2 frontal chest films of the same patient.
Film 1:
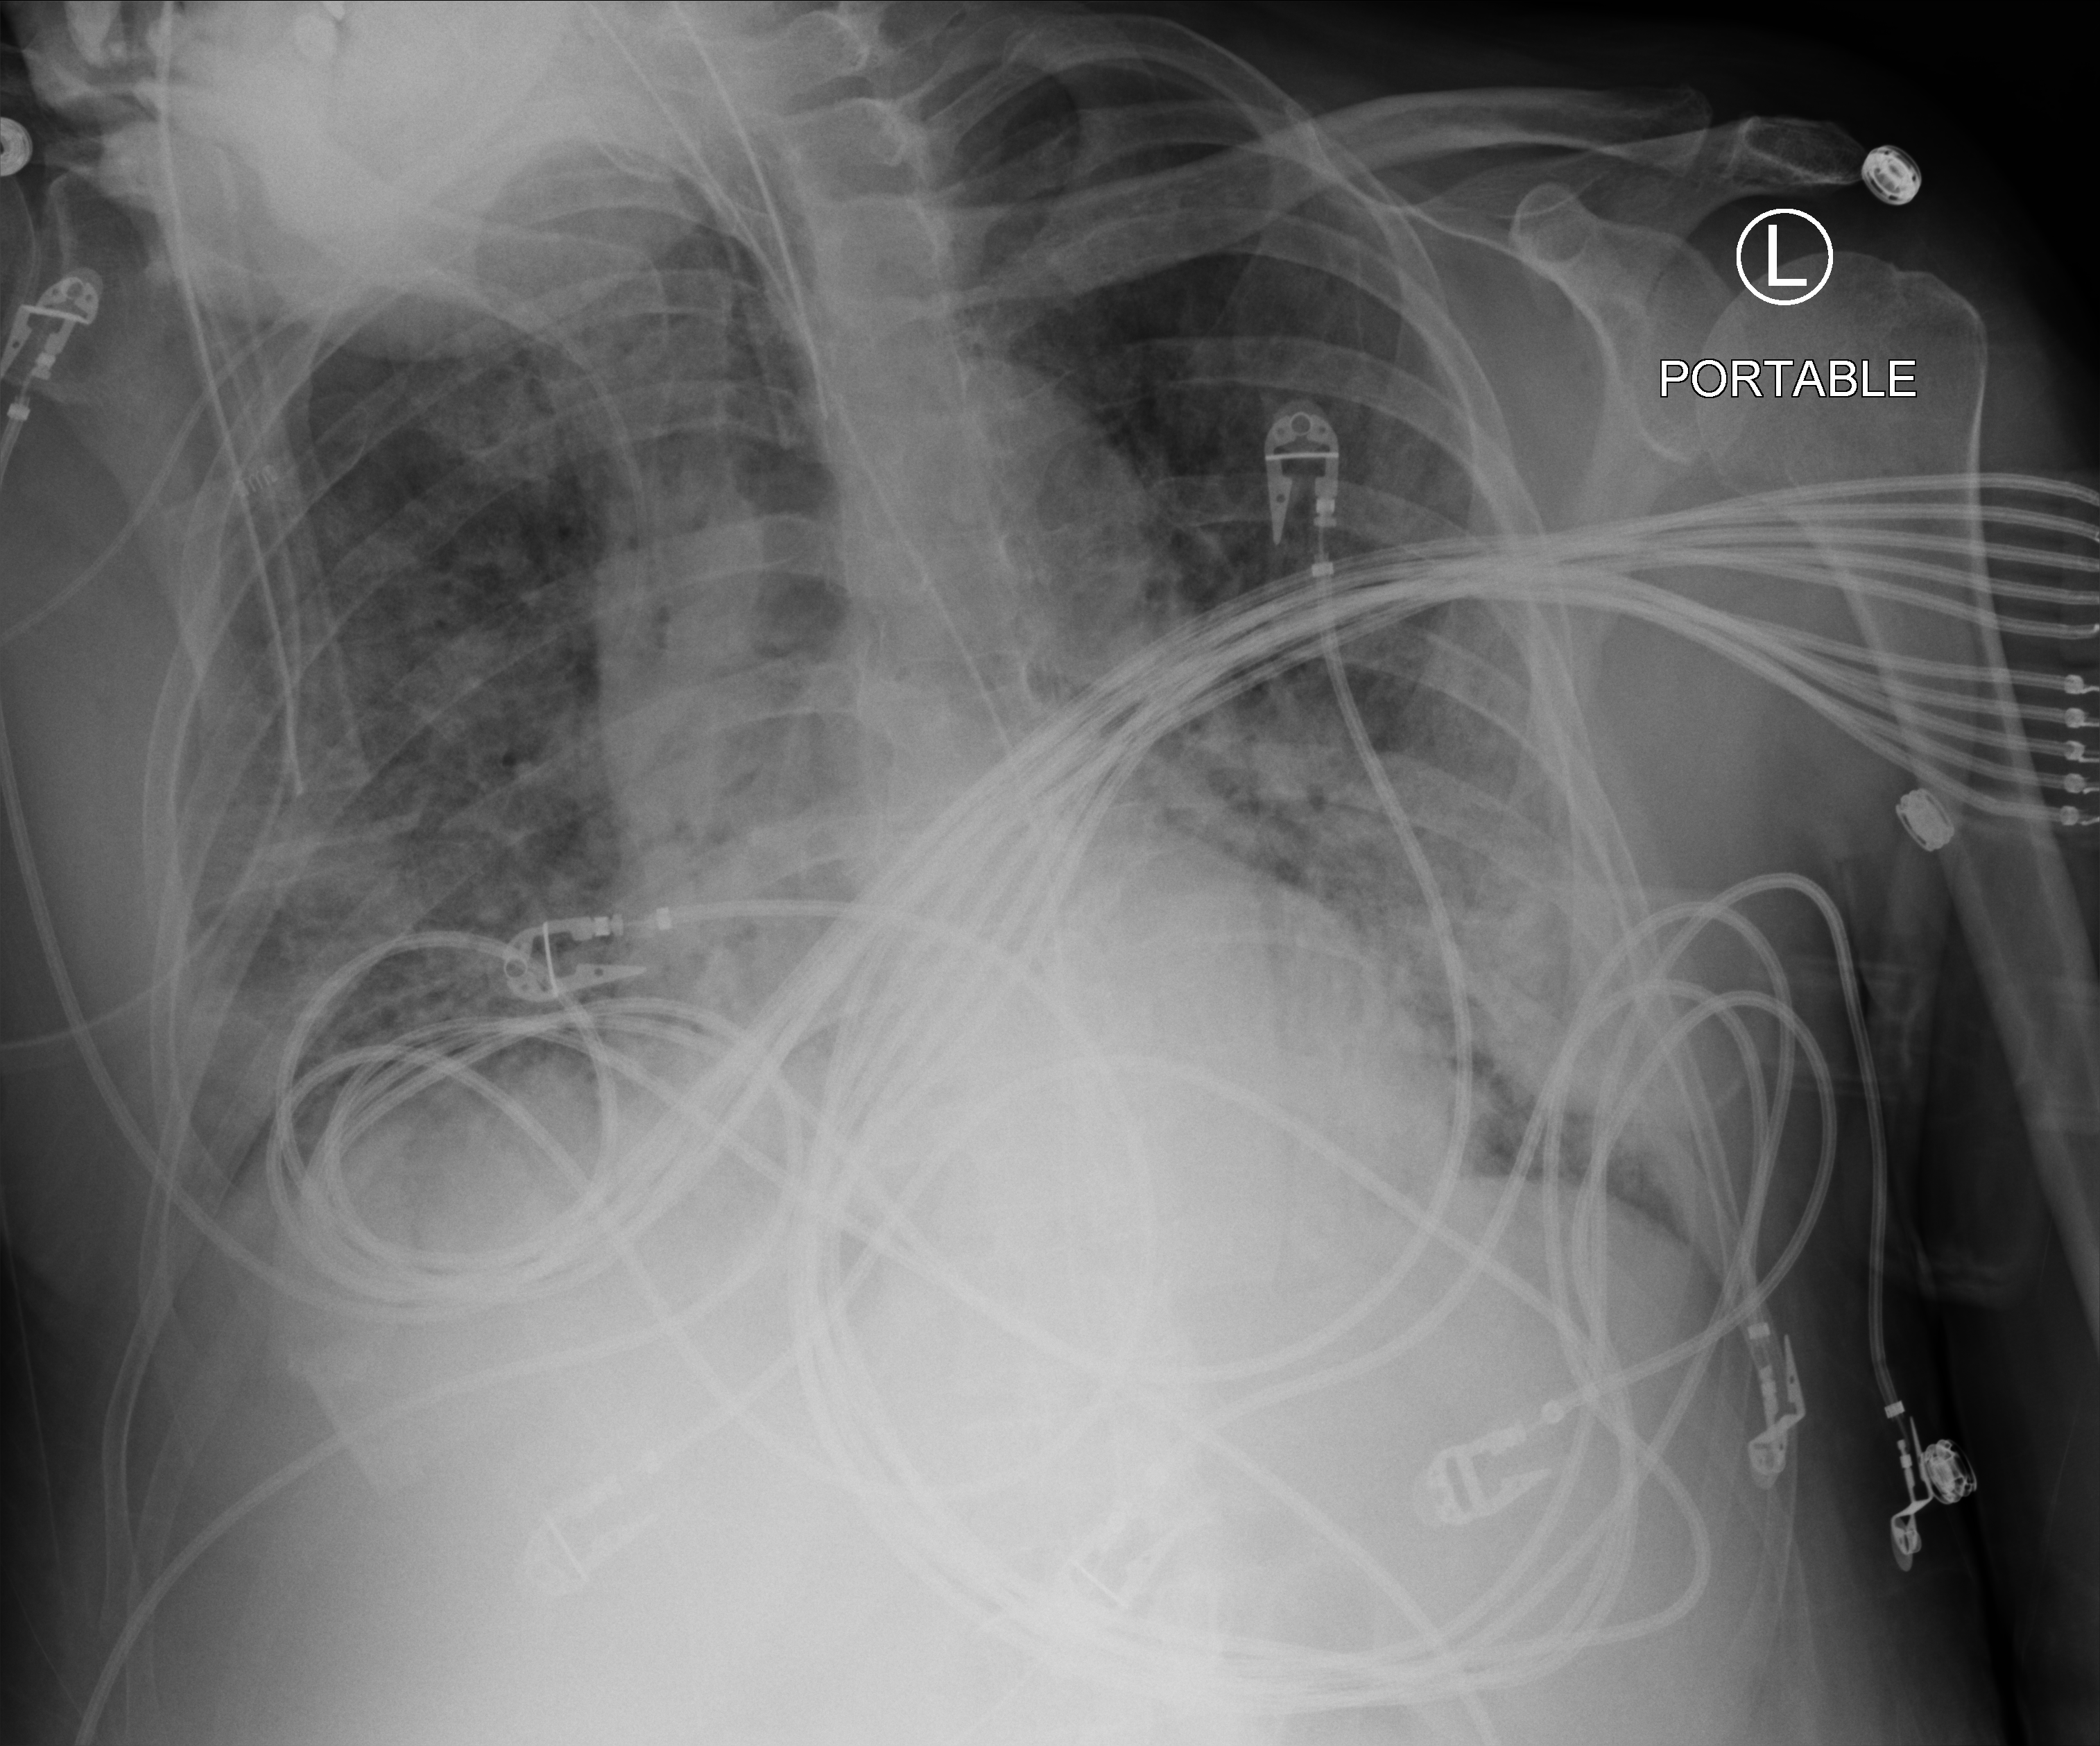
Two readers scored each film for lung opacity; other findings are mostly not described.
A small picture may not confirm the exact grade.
Right lung: one reader saw mixed opacity, mostly consolidation, involving 51–75%; the other saw mixed opacity, mostly ground-glass, involving over 75%. Left lung: one reader saw mixed opacity, mostly consolidation, involving 51–75%; the other saw mixed opacity, mostly ground-glass, involving over 75%.
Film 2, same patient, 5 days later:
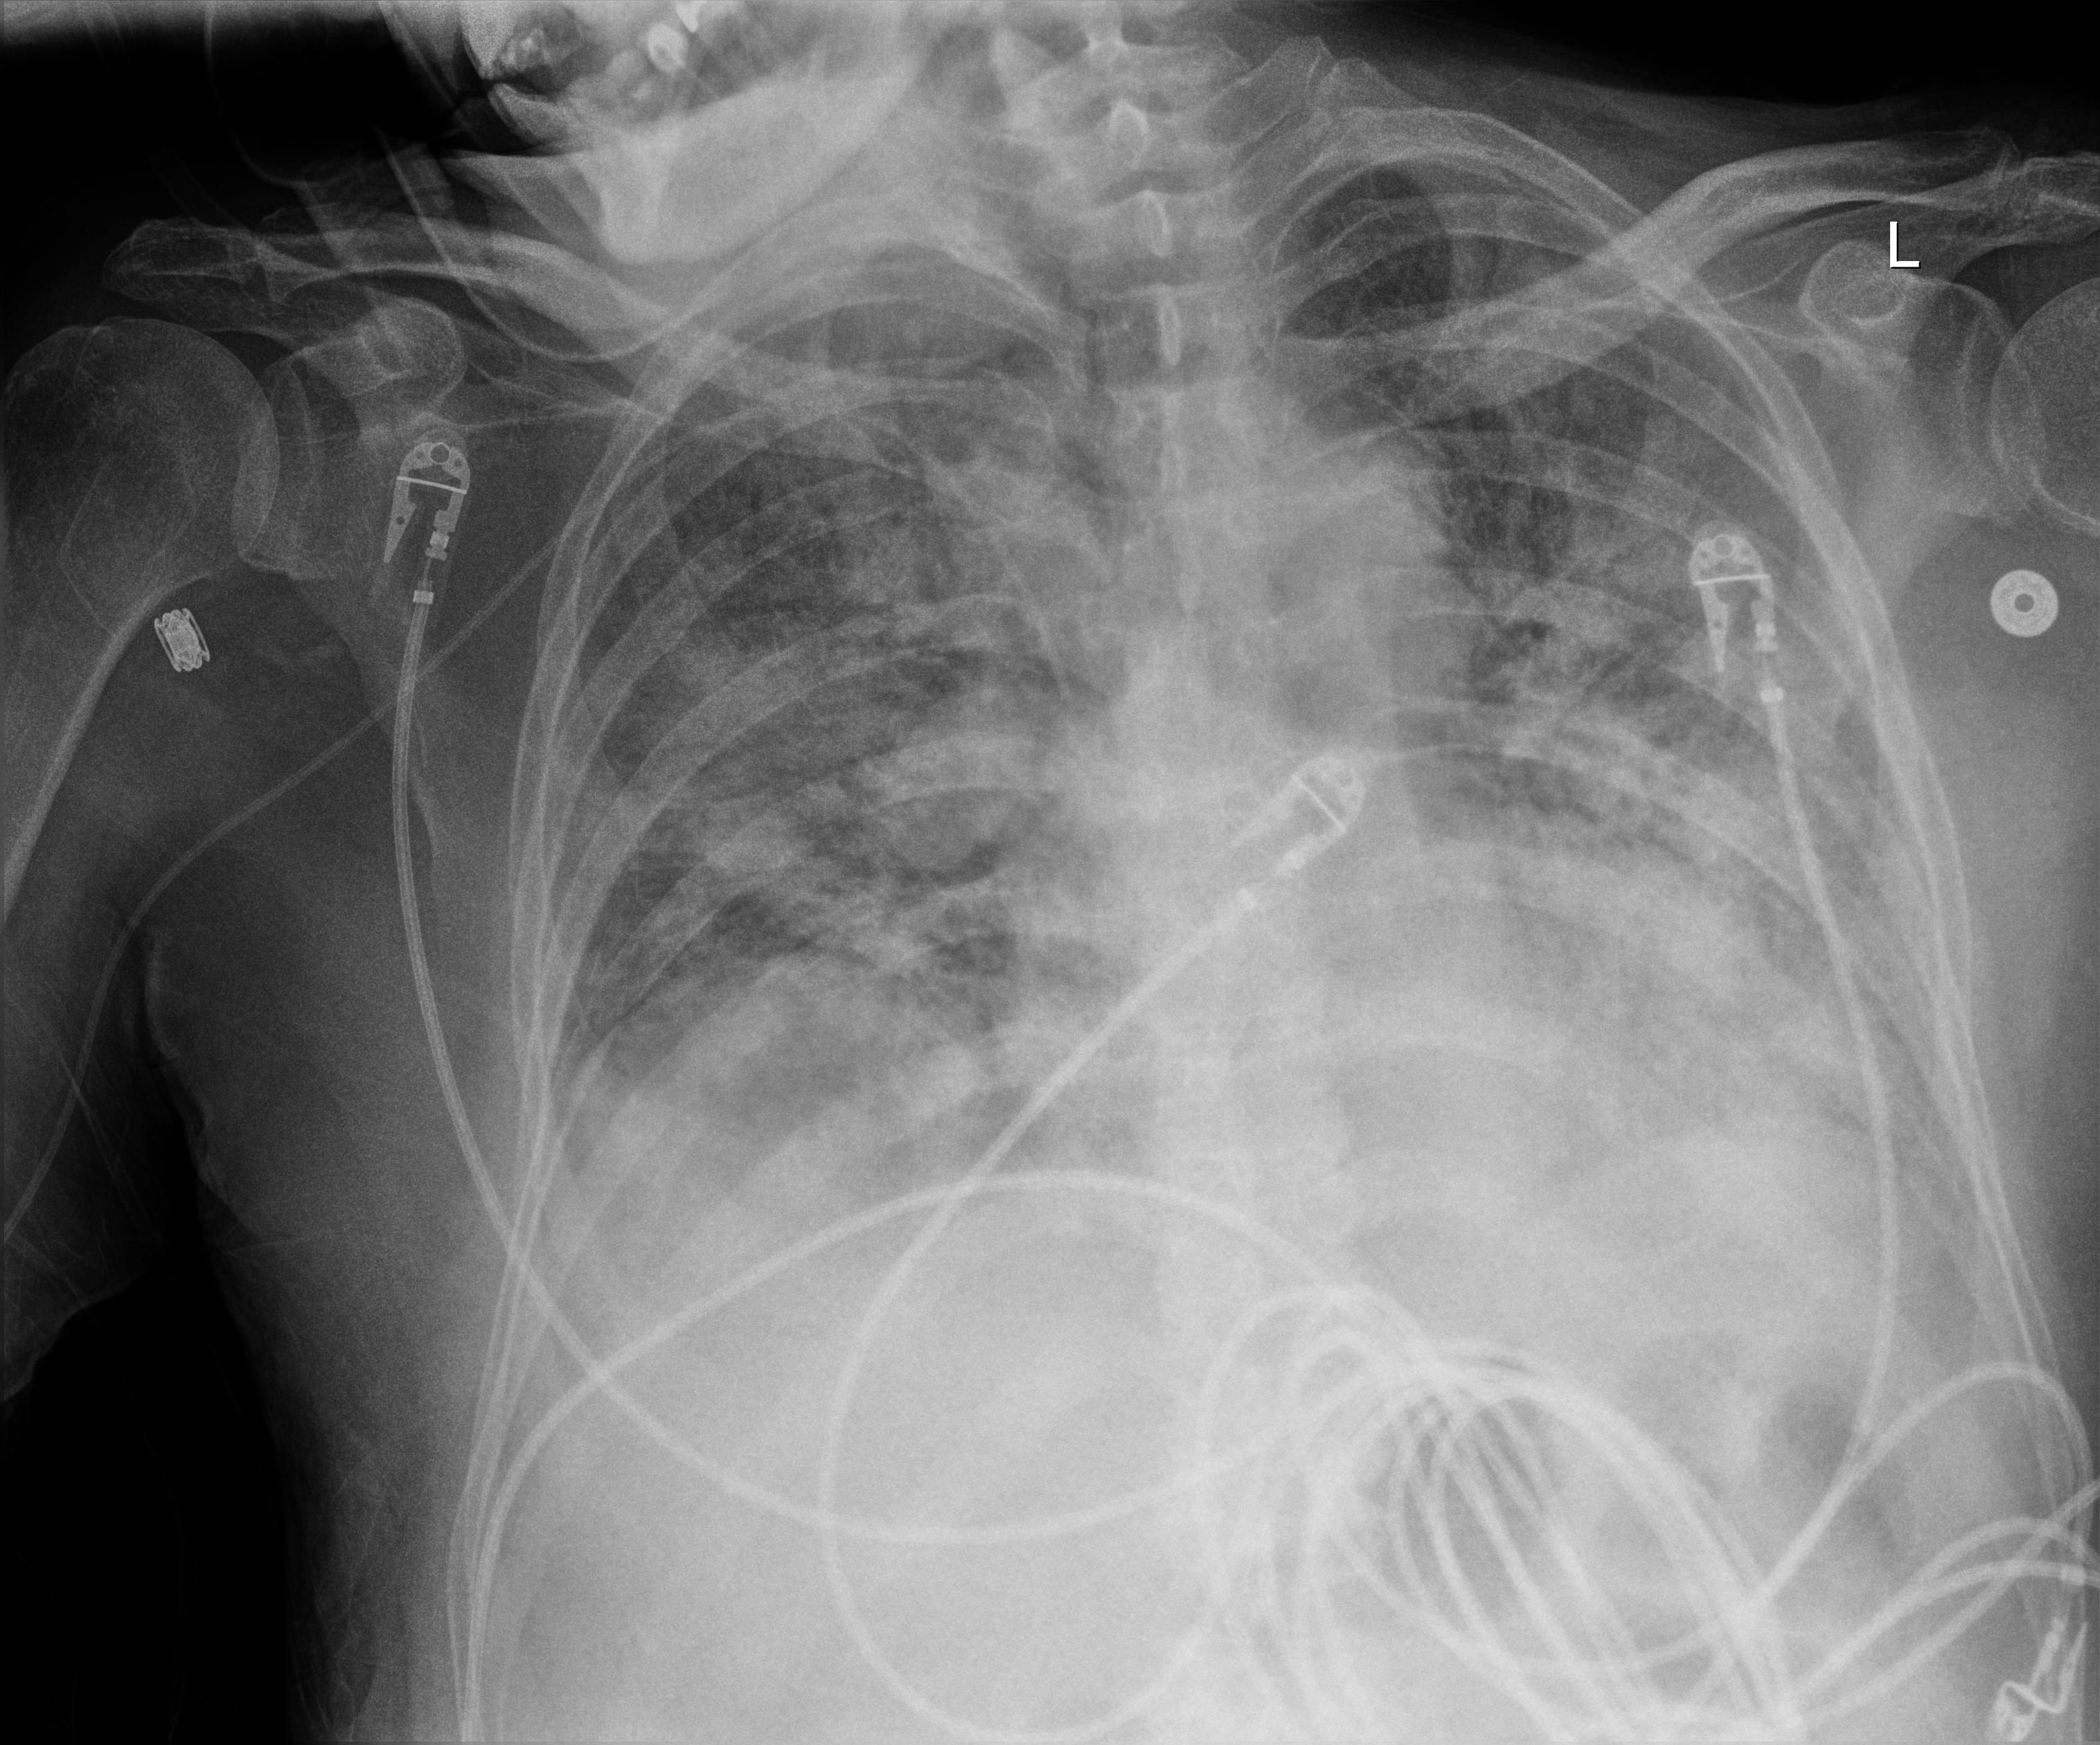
Right lung: one reader saw mixed opacity, mostly consolidation, involving over 75%; the other saw mixed opacity, mostly ground-glass, involving over 75%. Left lung: one reader saw mixed opacity, mostly consolidation, involving over 75%; the other saw mixed opacity, mostly ground-glass, involving over 75%.
From the first film to the last, mean total extent rose from 7 to 8 of 8.